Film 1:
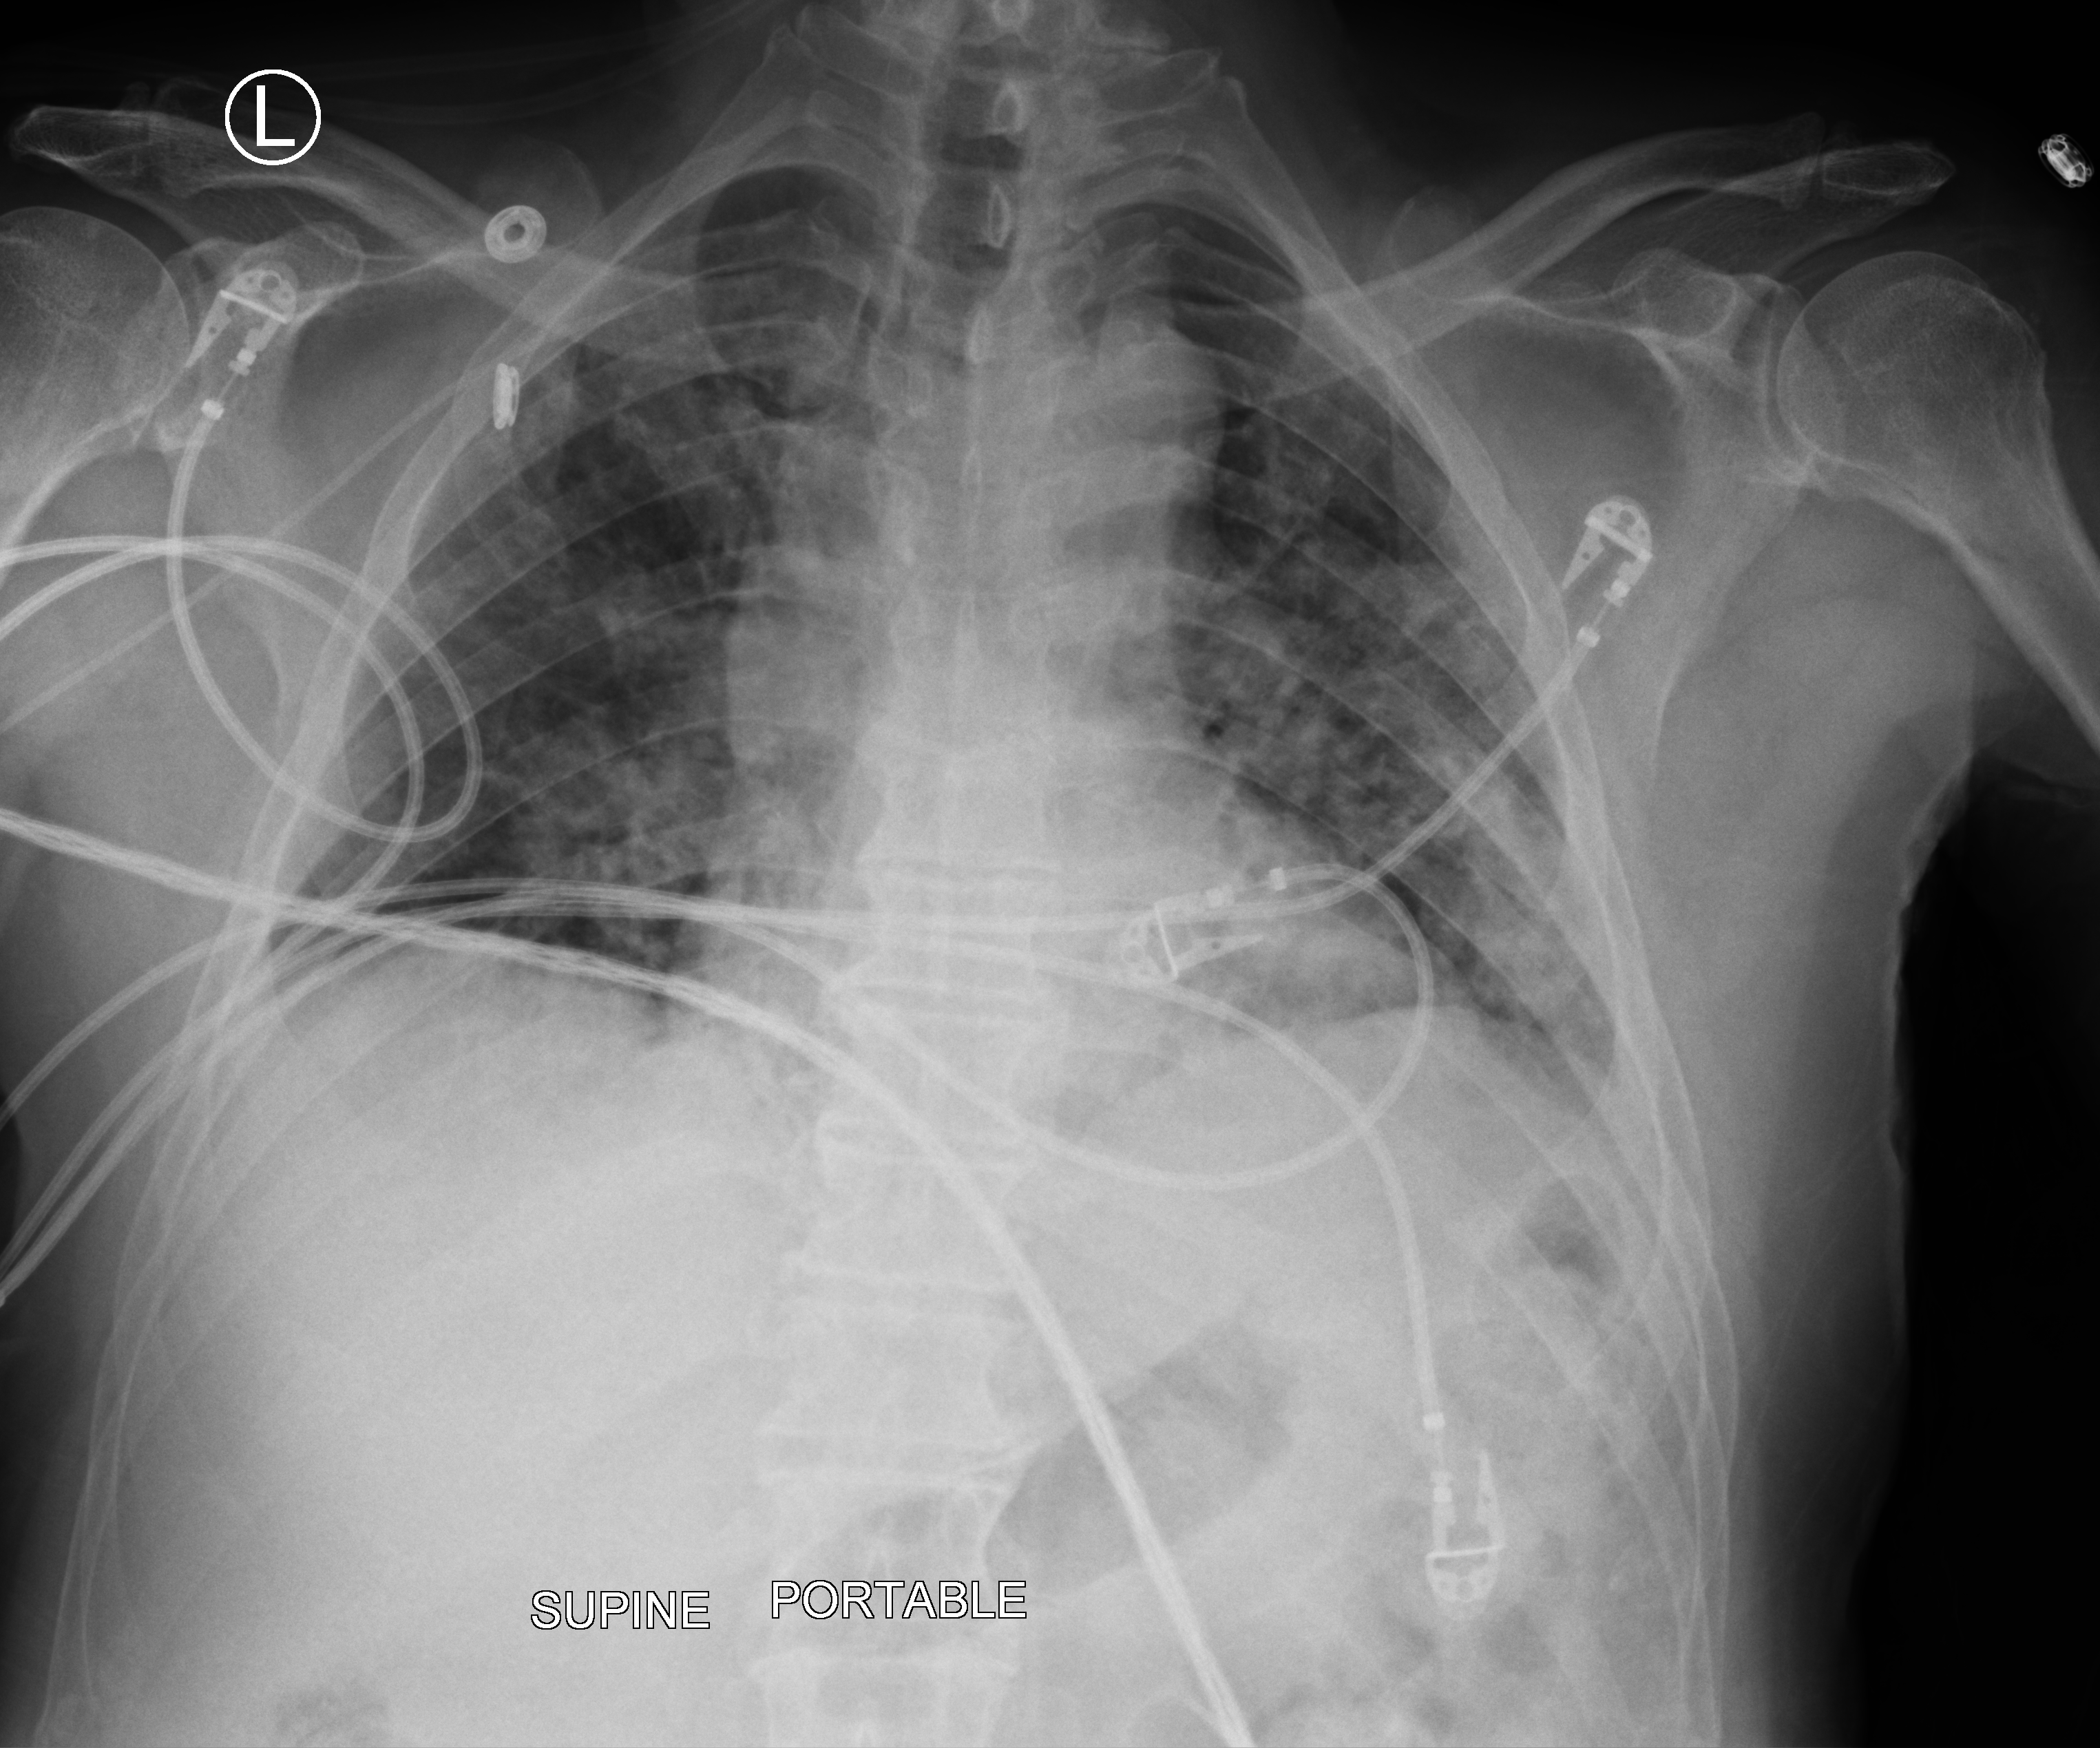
Frontal chest film.
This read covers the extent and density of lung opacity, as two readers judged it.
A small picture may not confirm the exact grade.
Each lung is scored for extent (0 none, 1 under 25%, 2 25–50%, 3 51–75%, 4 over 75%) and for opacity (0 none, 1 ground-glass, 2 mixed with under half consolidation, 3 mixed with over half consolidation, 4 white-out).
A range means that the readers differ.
Right lung extent 2, opacity 2; left lung extent 2–3, opacity 2–3. Mean totals: extent 4.5 of 8, opacity 4.5 of 8.
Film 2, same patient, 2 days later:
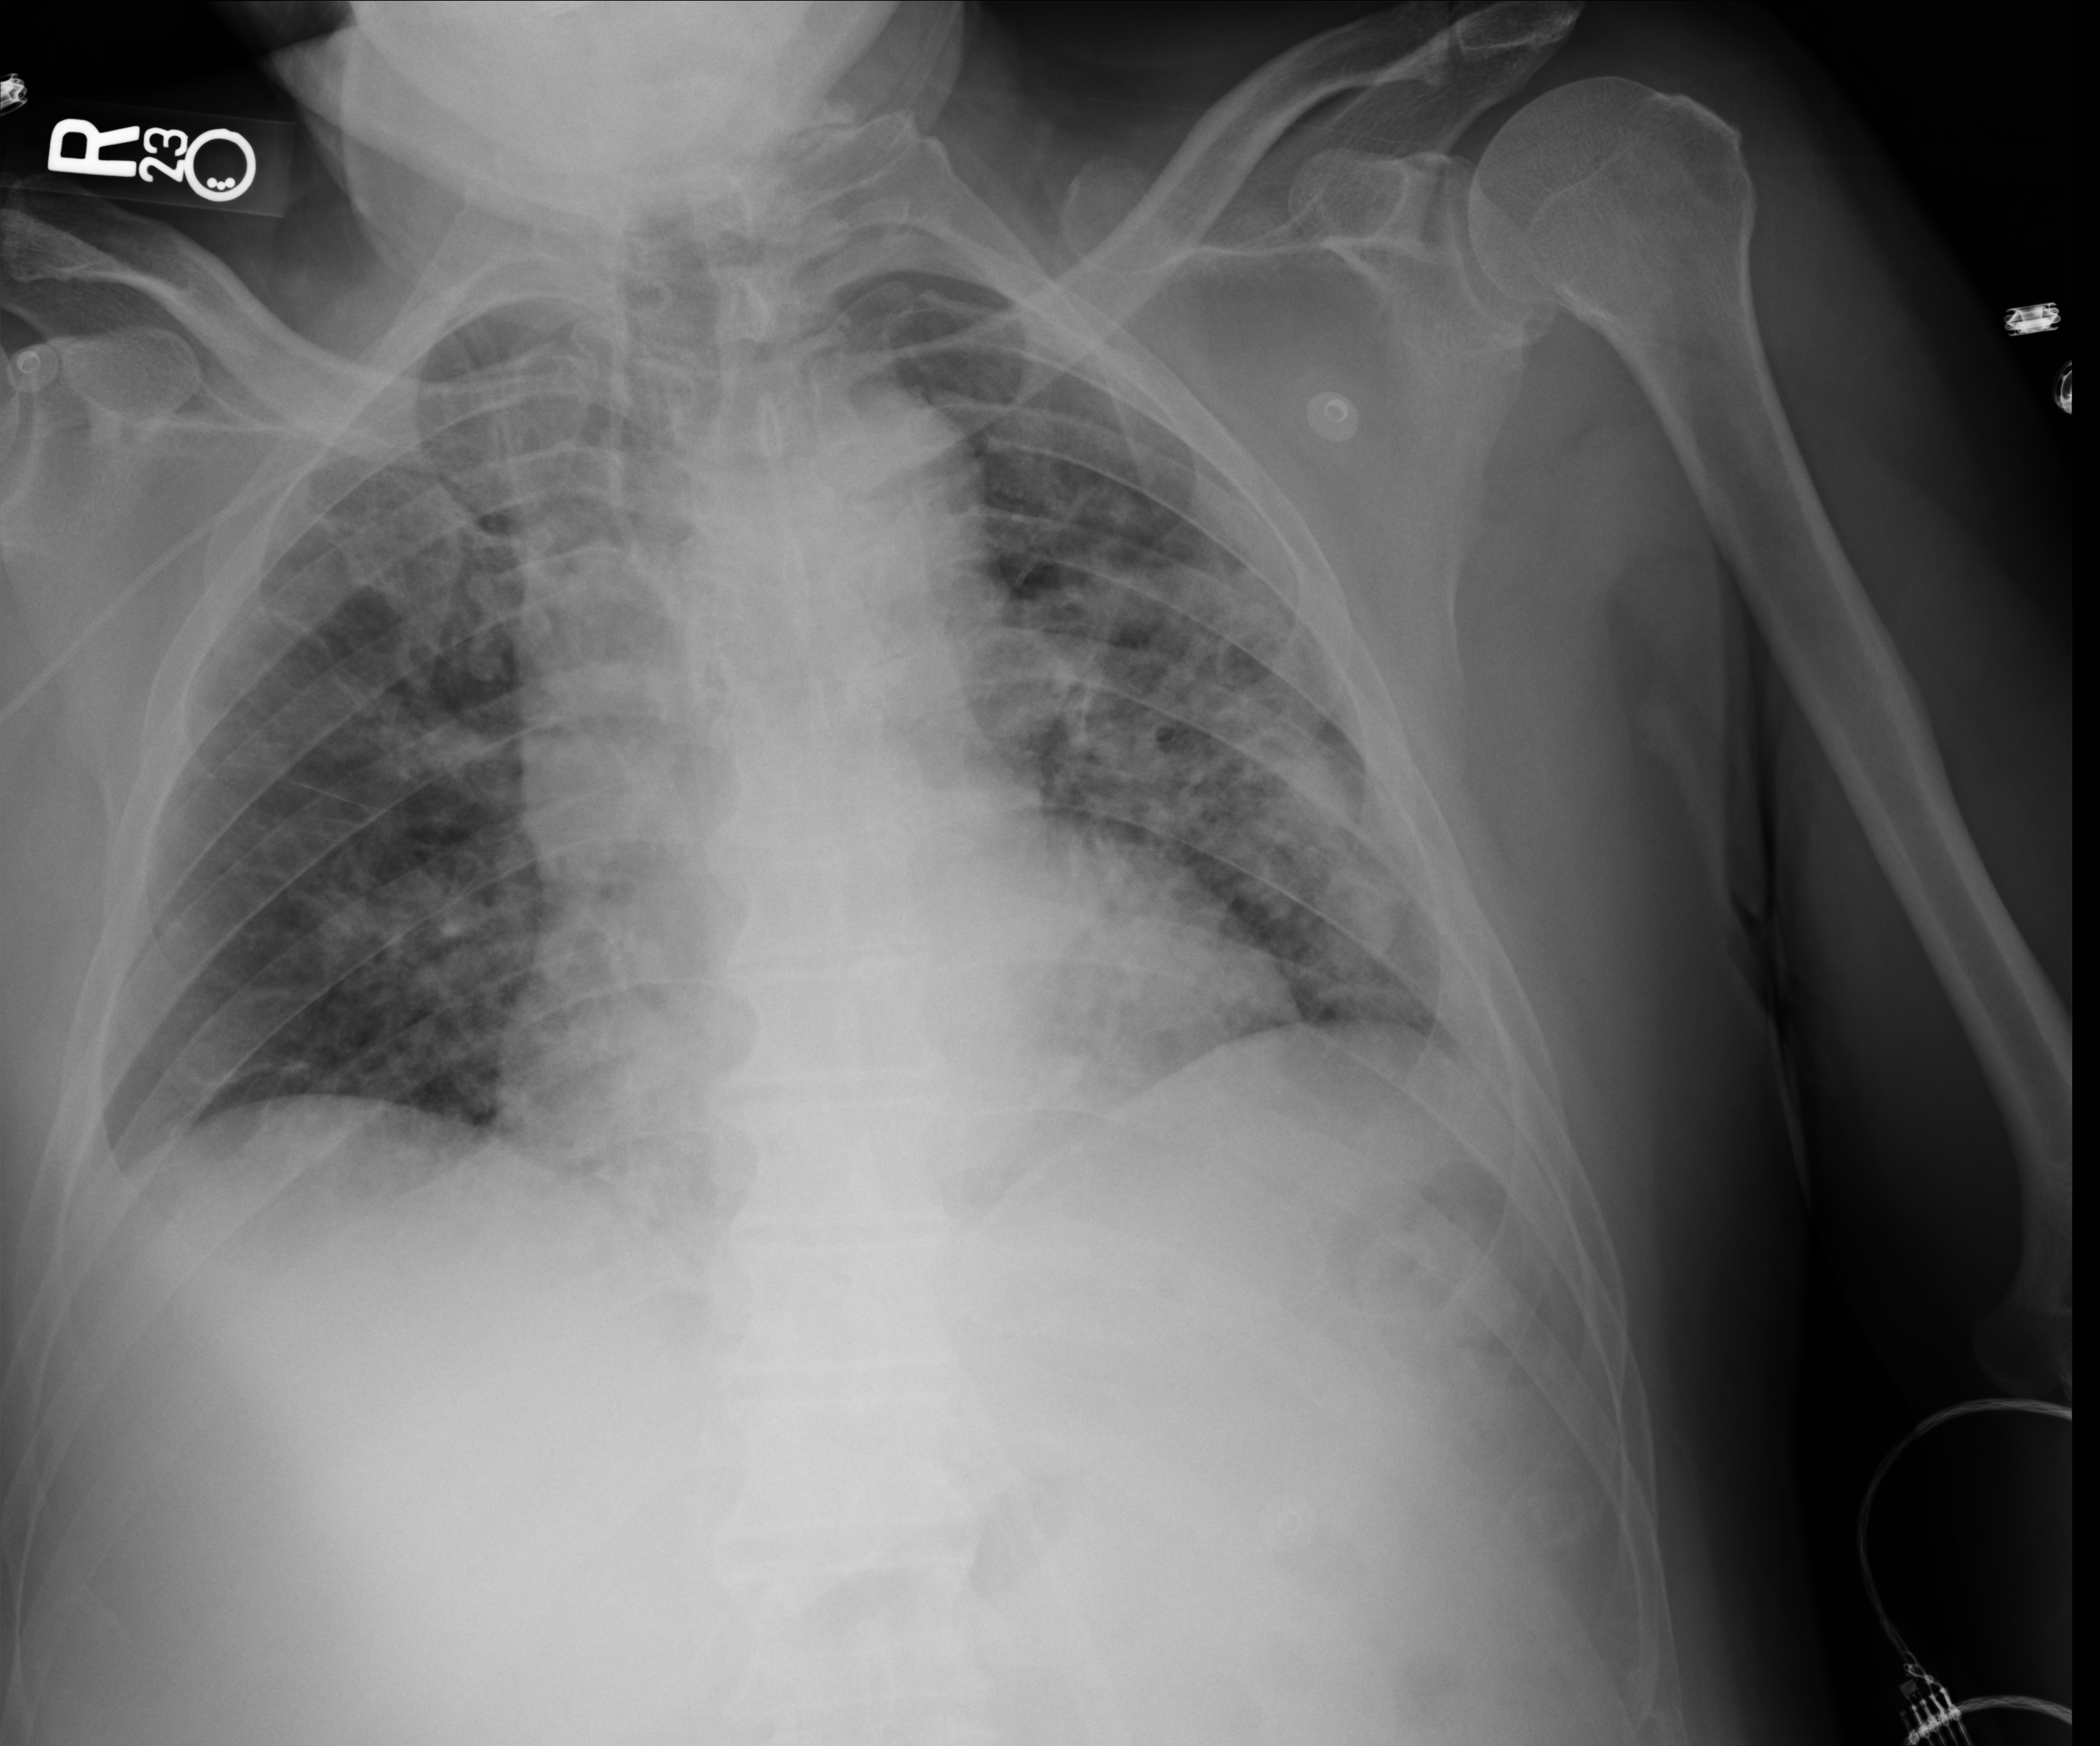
Right lung extent 2, opacity 2; left lung extent 2–3, opacity 2–3. Mean totals: extent 4.5 of 8, opacity 4.5 of 8.
The first and last films have the same mean total extent, 4.5 of 8.